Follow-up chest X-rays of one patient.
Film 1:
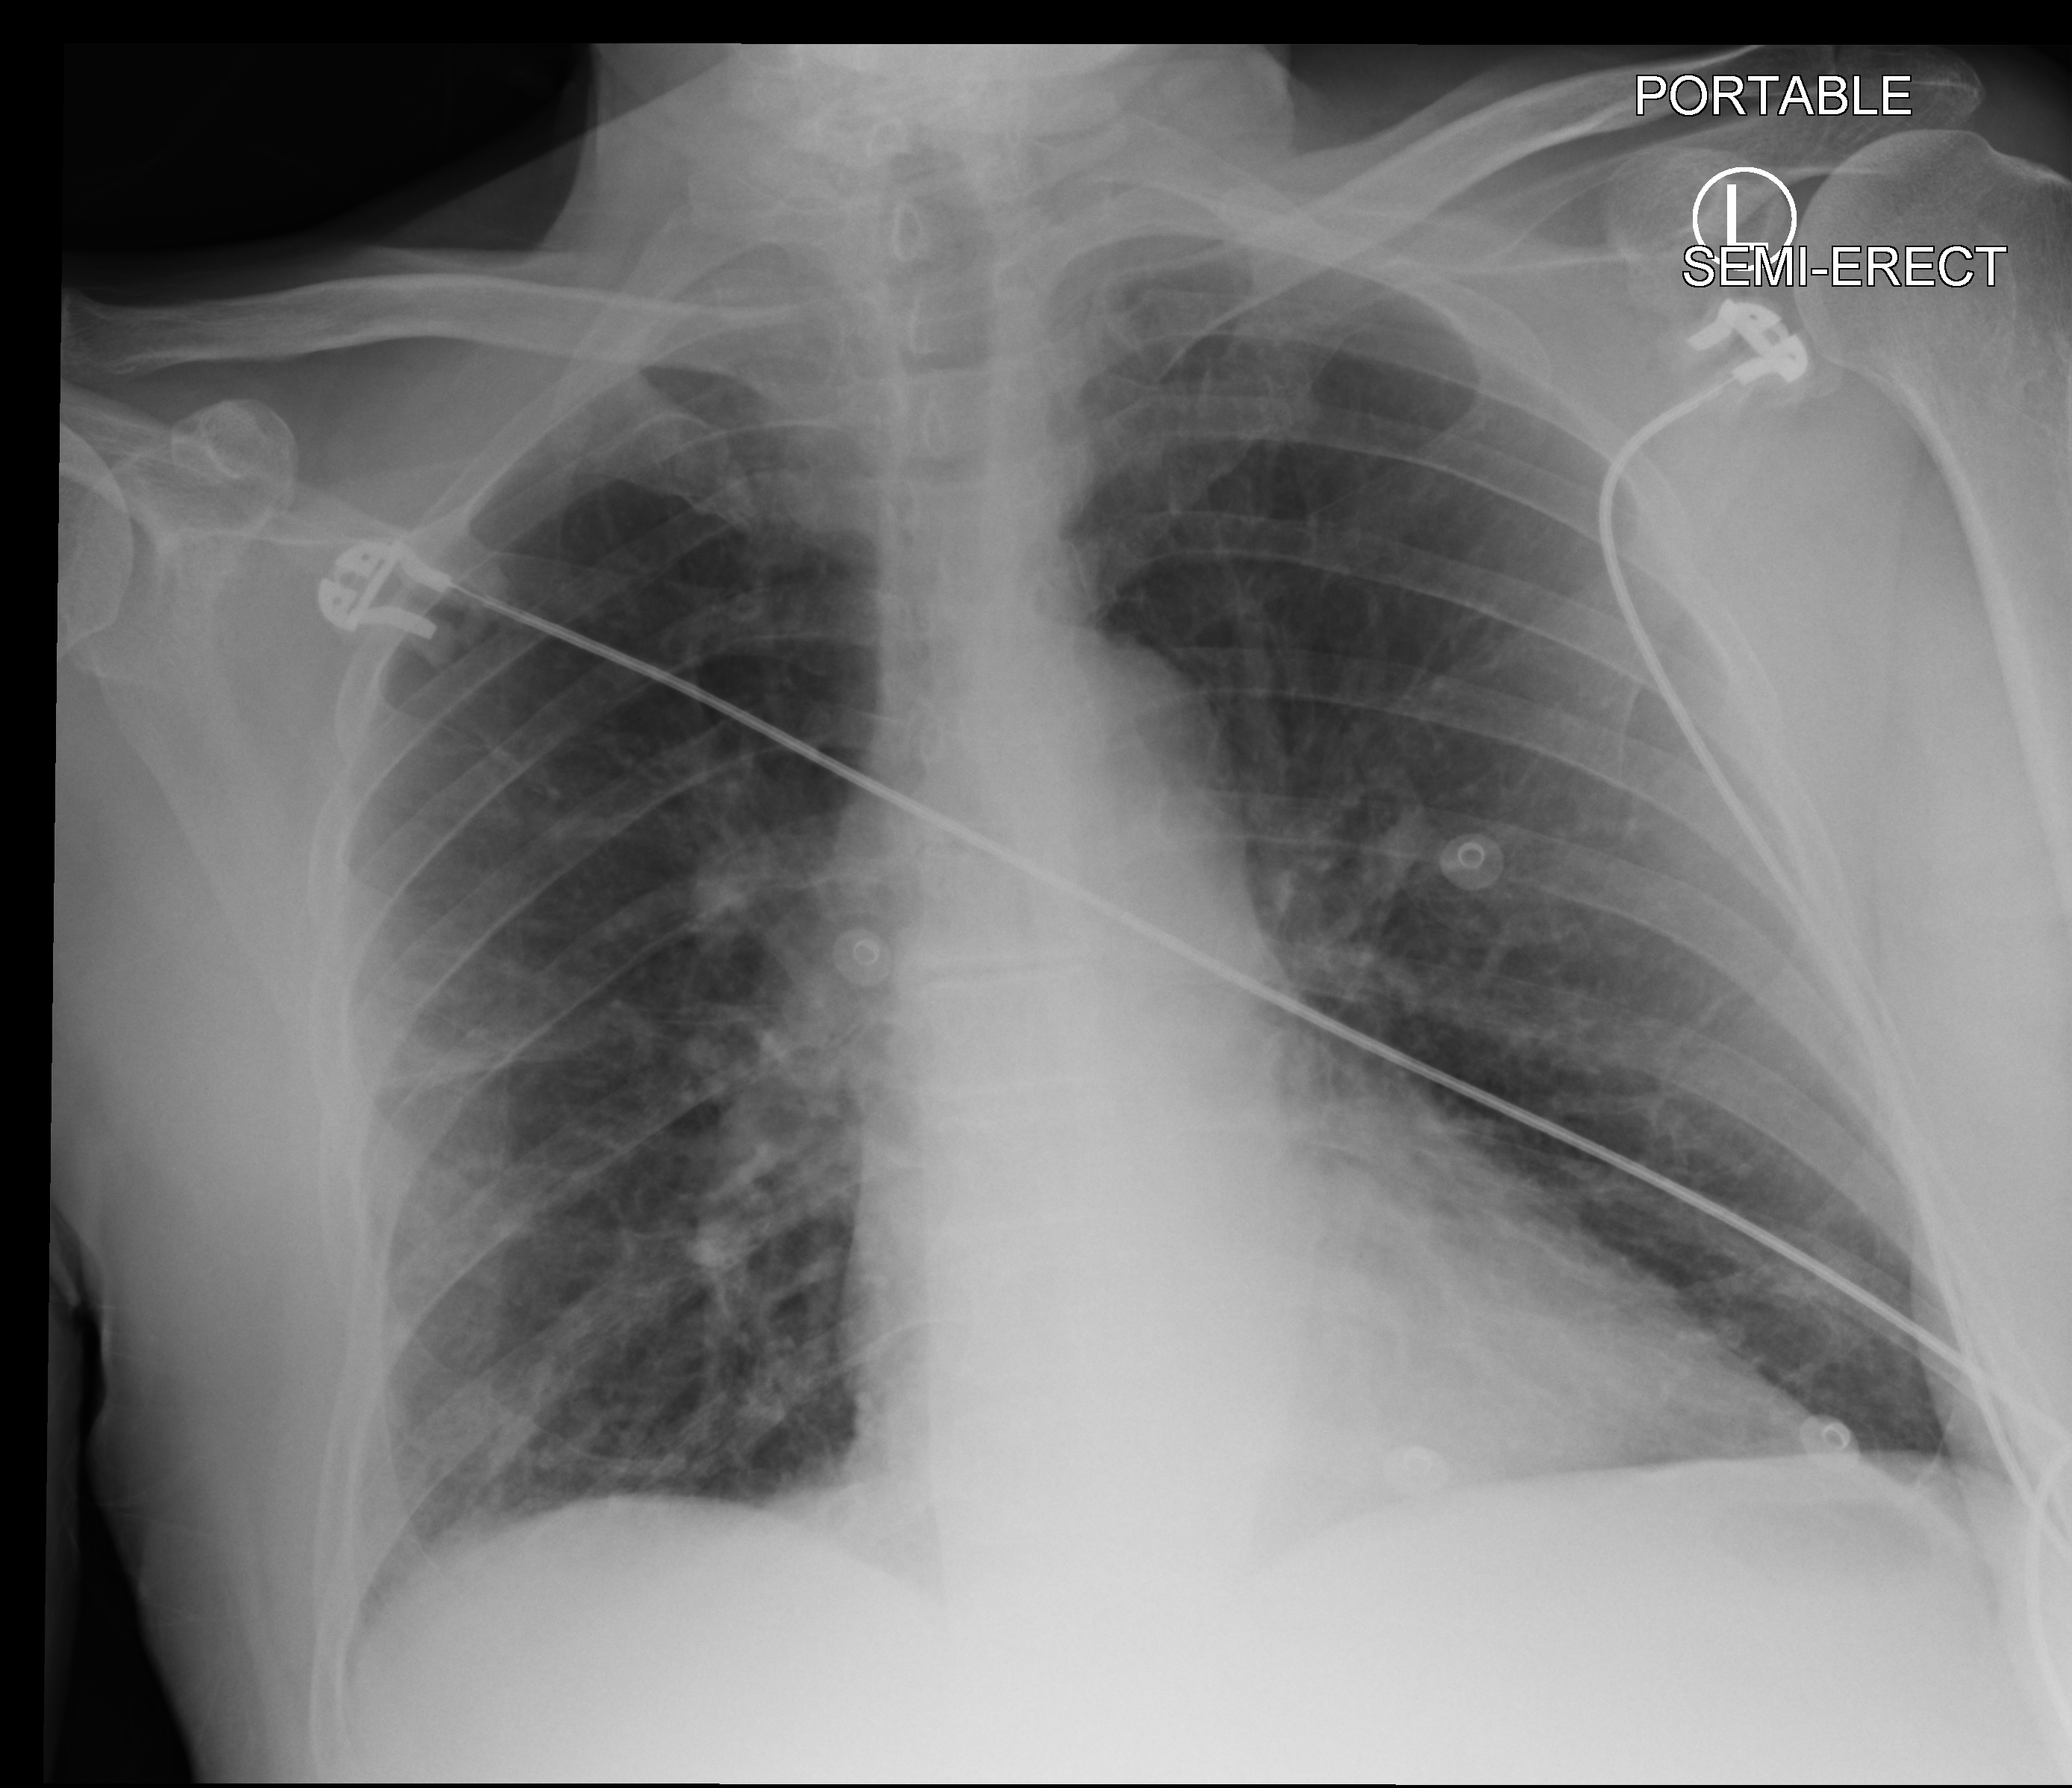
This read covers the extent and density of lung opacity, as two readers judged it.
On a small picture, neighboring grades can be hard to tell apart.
Right lung: ground-glass opacity, involving under 25%. Left lung: clear to one reader; ground-glass opacity involving under 25% to the other.
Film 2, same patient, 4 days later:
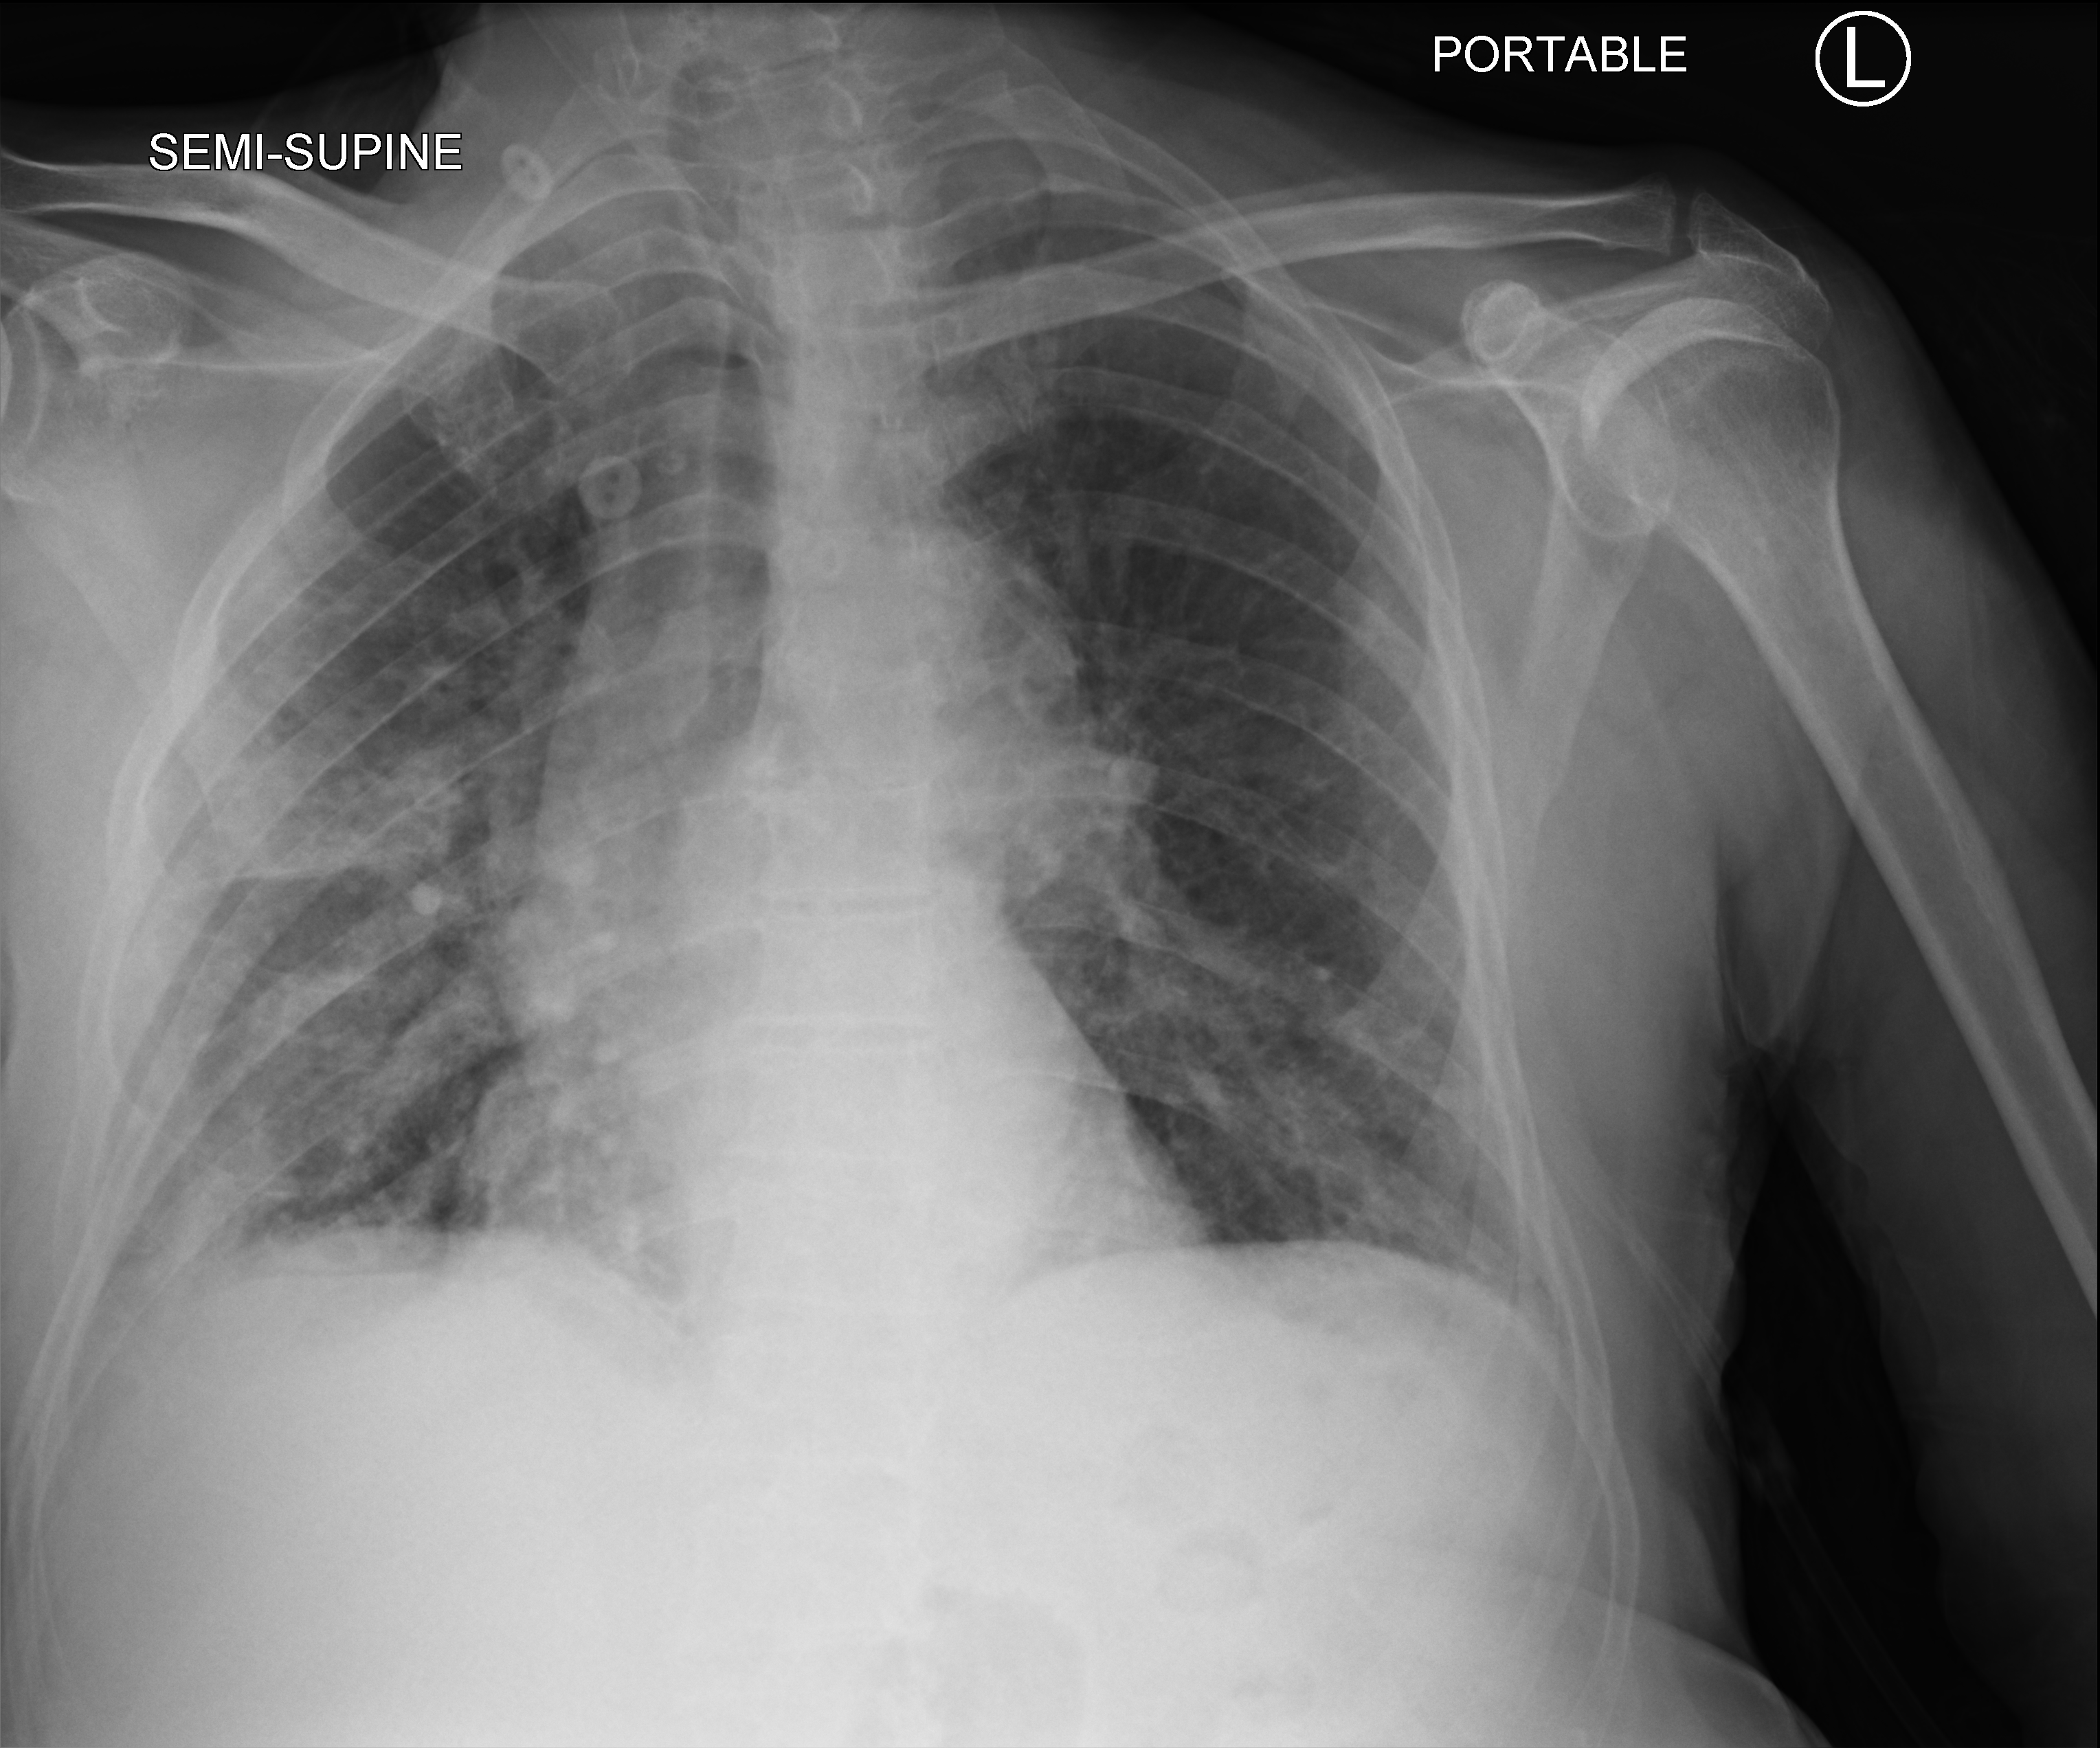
Right lung: one reader saw ground-glass opacity, involving 25–50%; the other saw mixed opacity, mostly ground-glass, involving 51–75%. Left lung: ground-glass opacity, involving up to 50% (readers differ).
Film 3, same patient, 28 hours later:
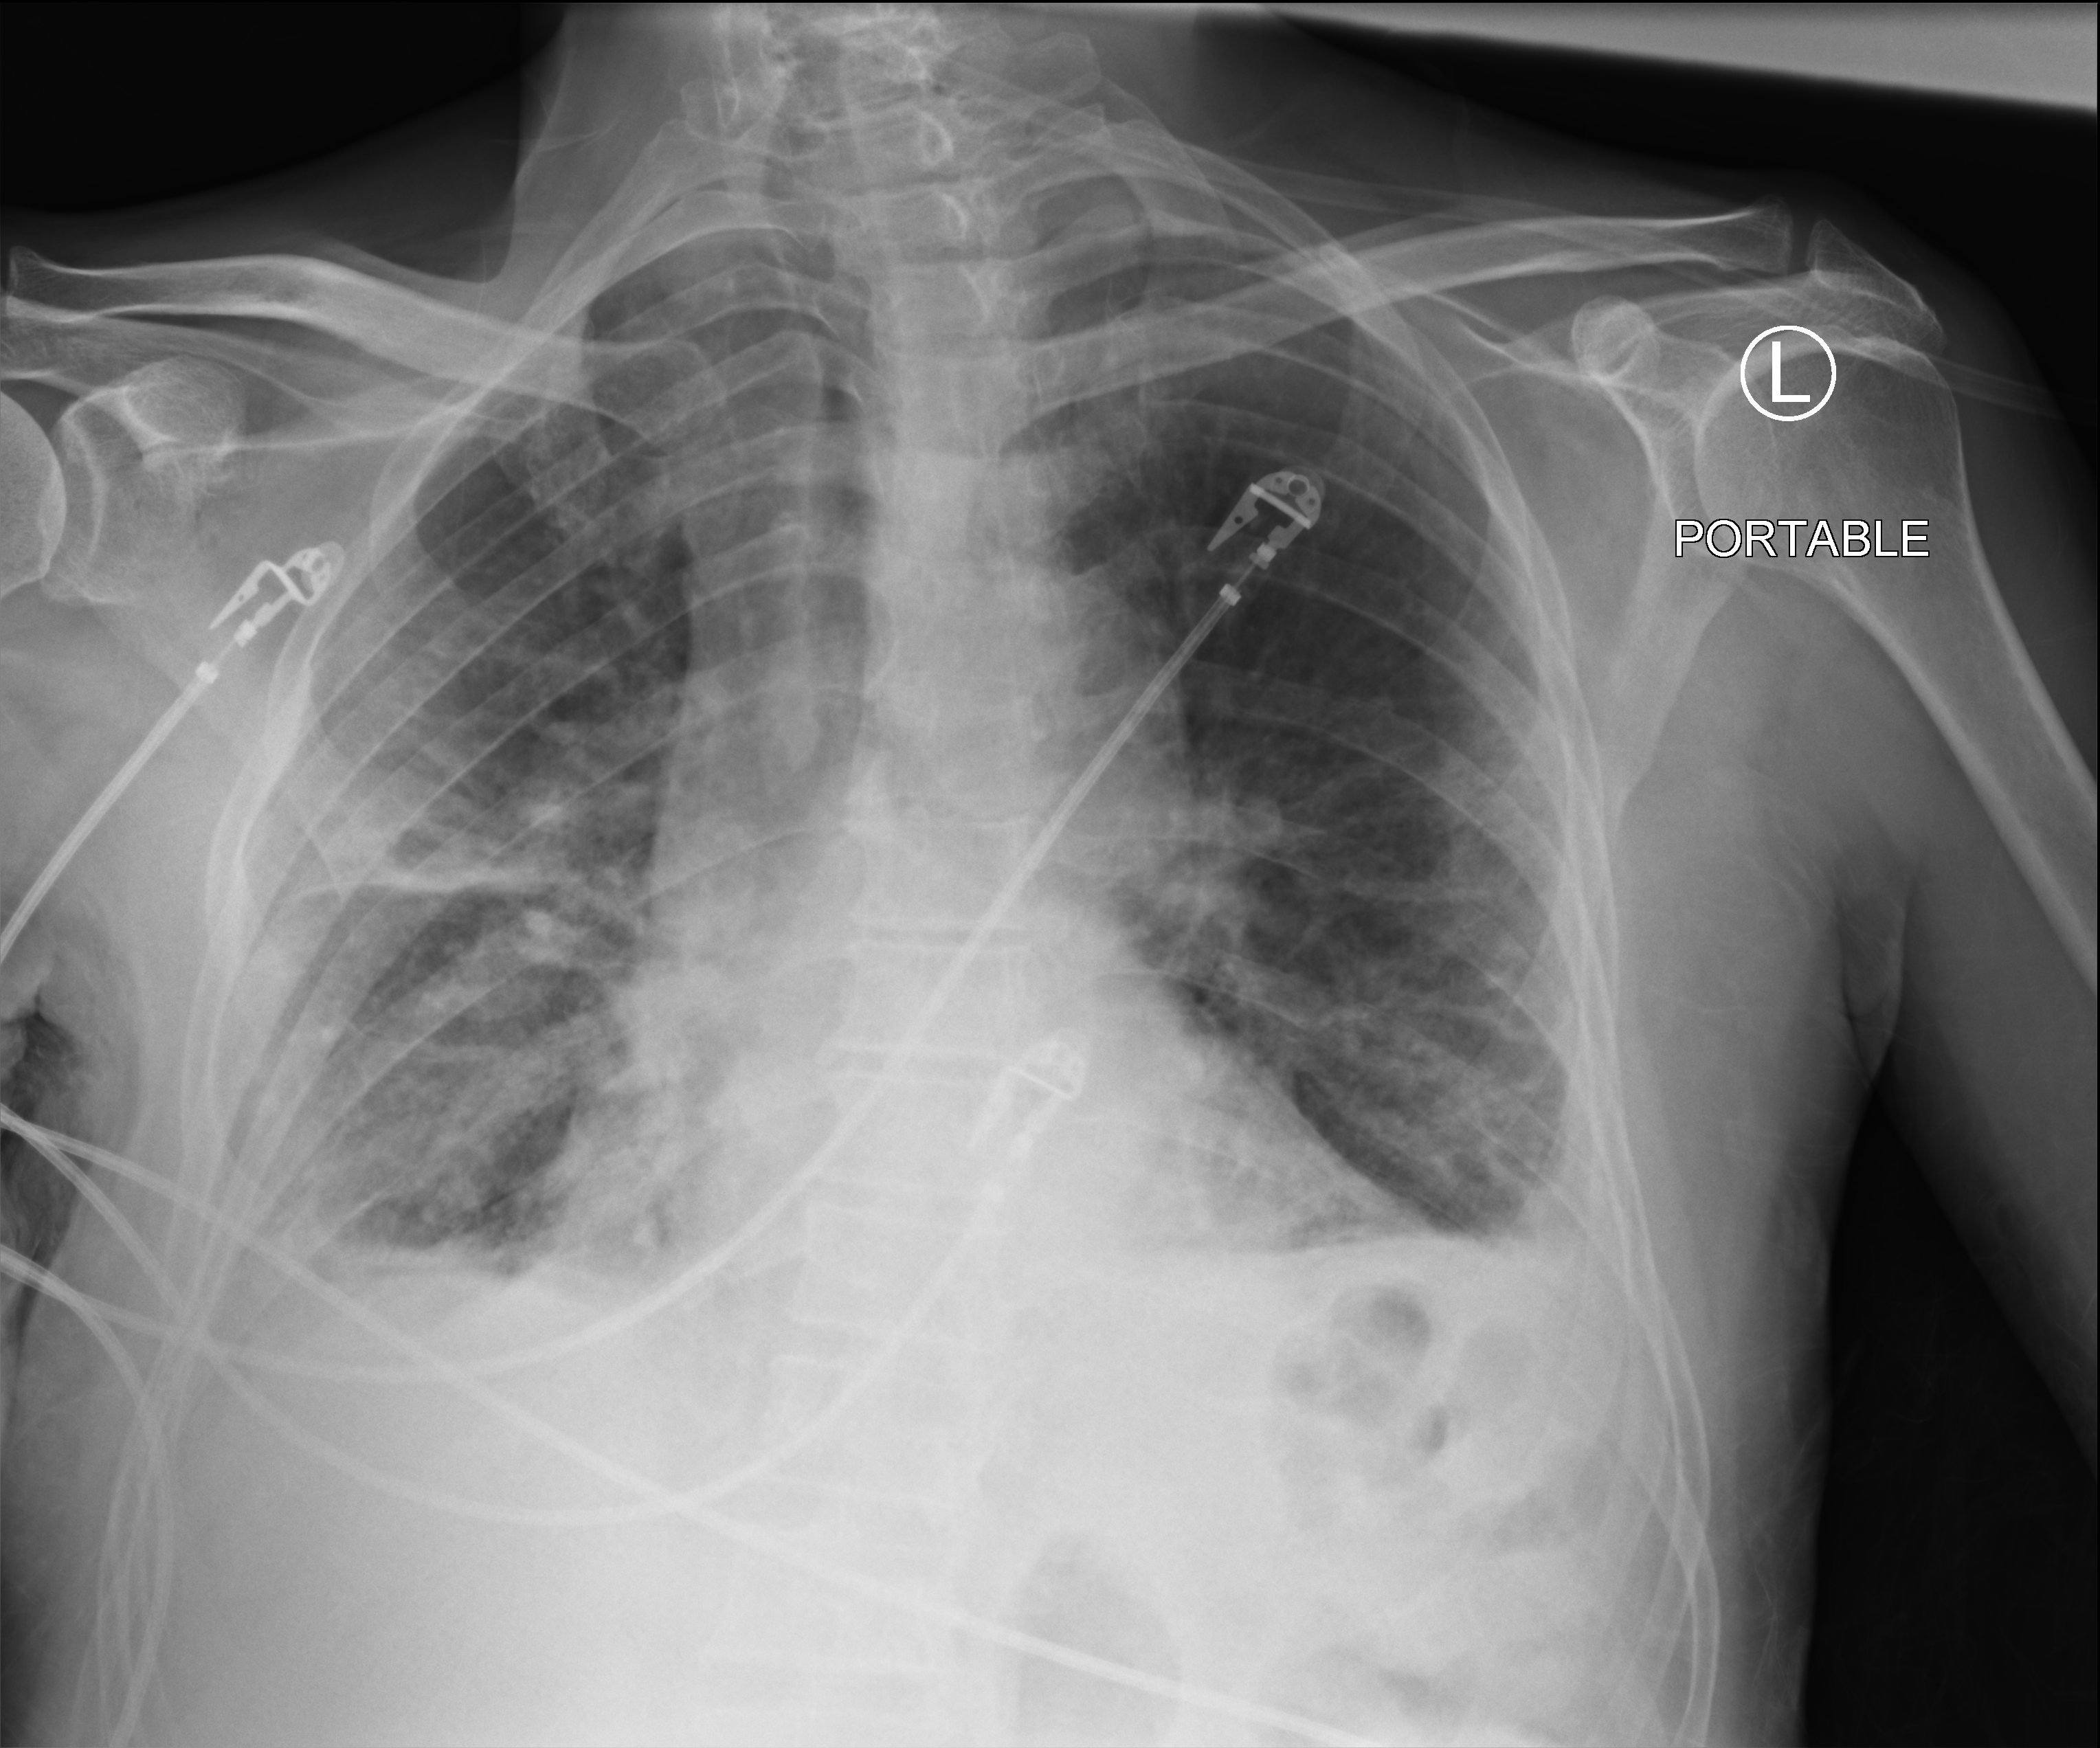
Right lung: one reader saw ground-glass opacity, involving 25–50%; the other saw mixed opacity, mostly ground-glass, involving 51–75%. Left lung: one reader saw ground-glass opacity, involving under 25%; the other saw mixed opacity, mostly ground-glass, involving 25–50%.
From the first film to the last, mean total extent rose from 1.5 to 4 of 8.